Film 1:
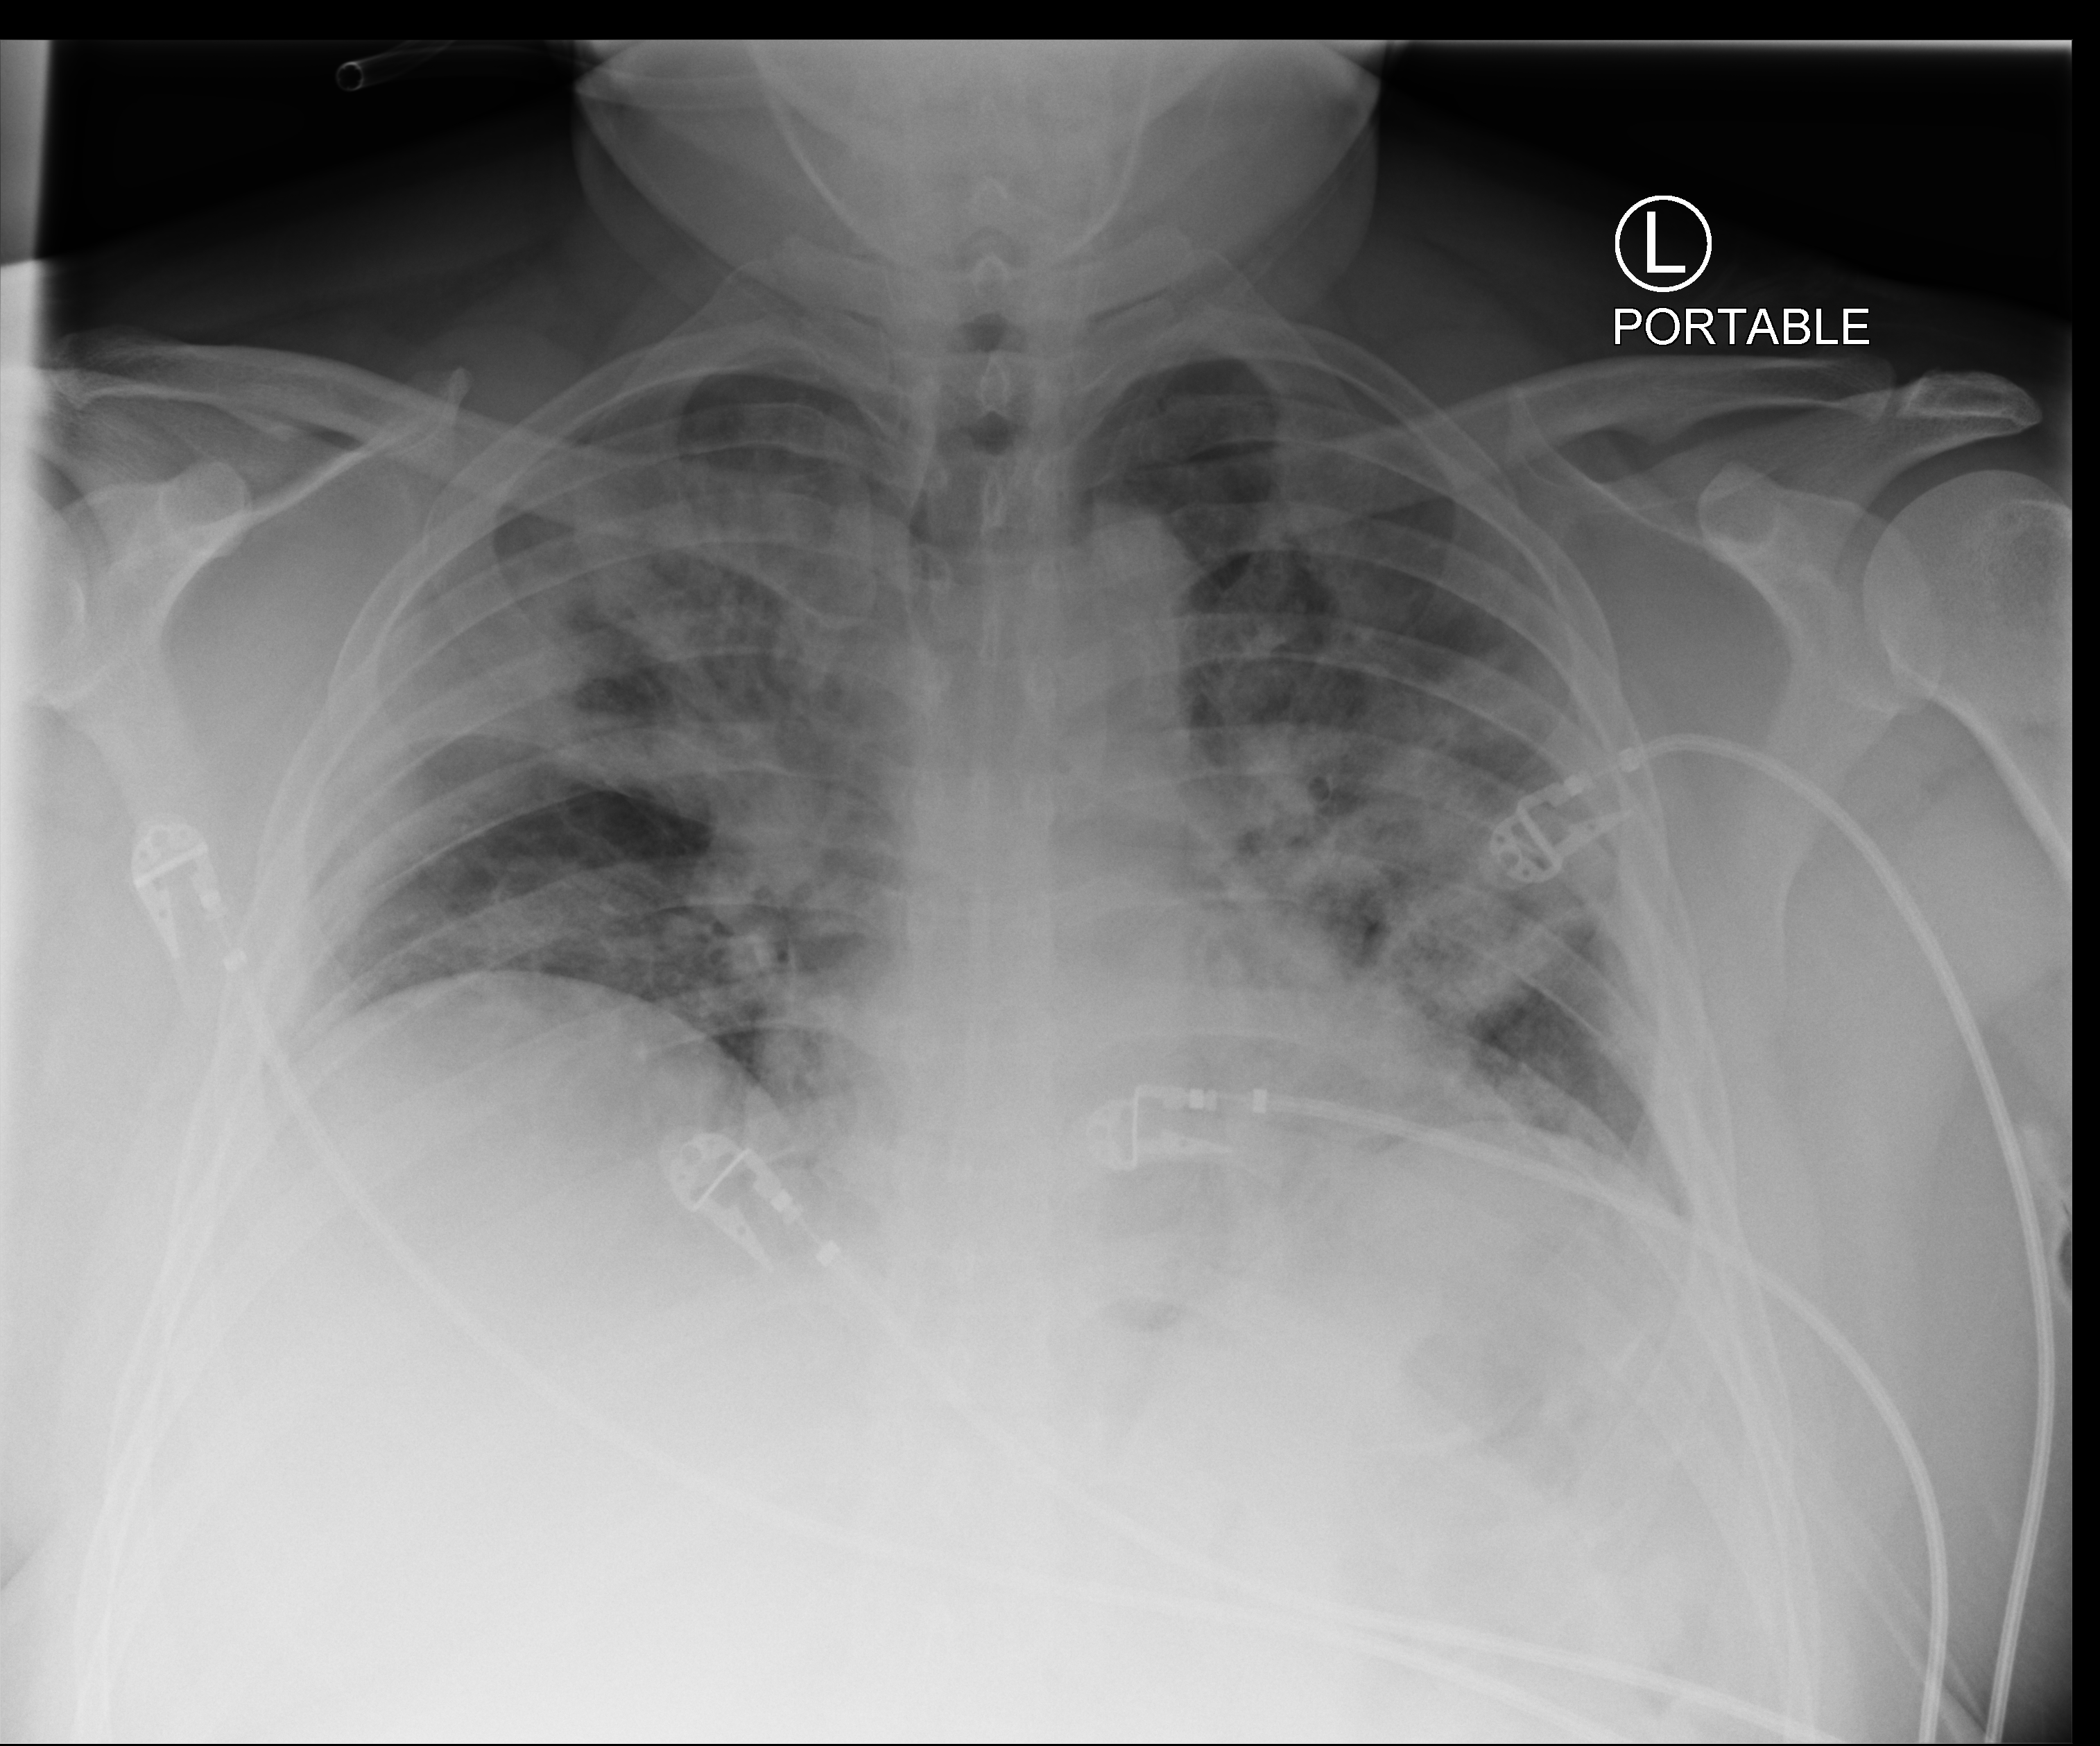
Frontal chest film.
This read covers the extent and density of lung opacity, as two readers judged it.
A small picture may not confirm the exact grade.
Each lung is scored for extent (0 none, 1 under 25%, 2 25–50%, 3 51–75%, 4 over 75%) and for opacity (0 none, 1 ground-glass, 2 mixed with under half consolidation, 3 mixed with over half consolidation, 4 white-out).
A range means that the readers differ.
Right lung extent 3–4, opacity 2–3; left lung extent 3–4, opacity 2–3. Mean totals: extent 7 of 8, opacity 5 of 8.
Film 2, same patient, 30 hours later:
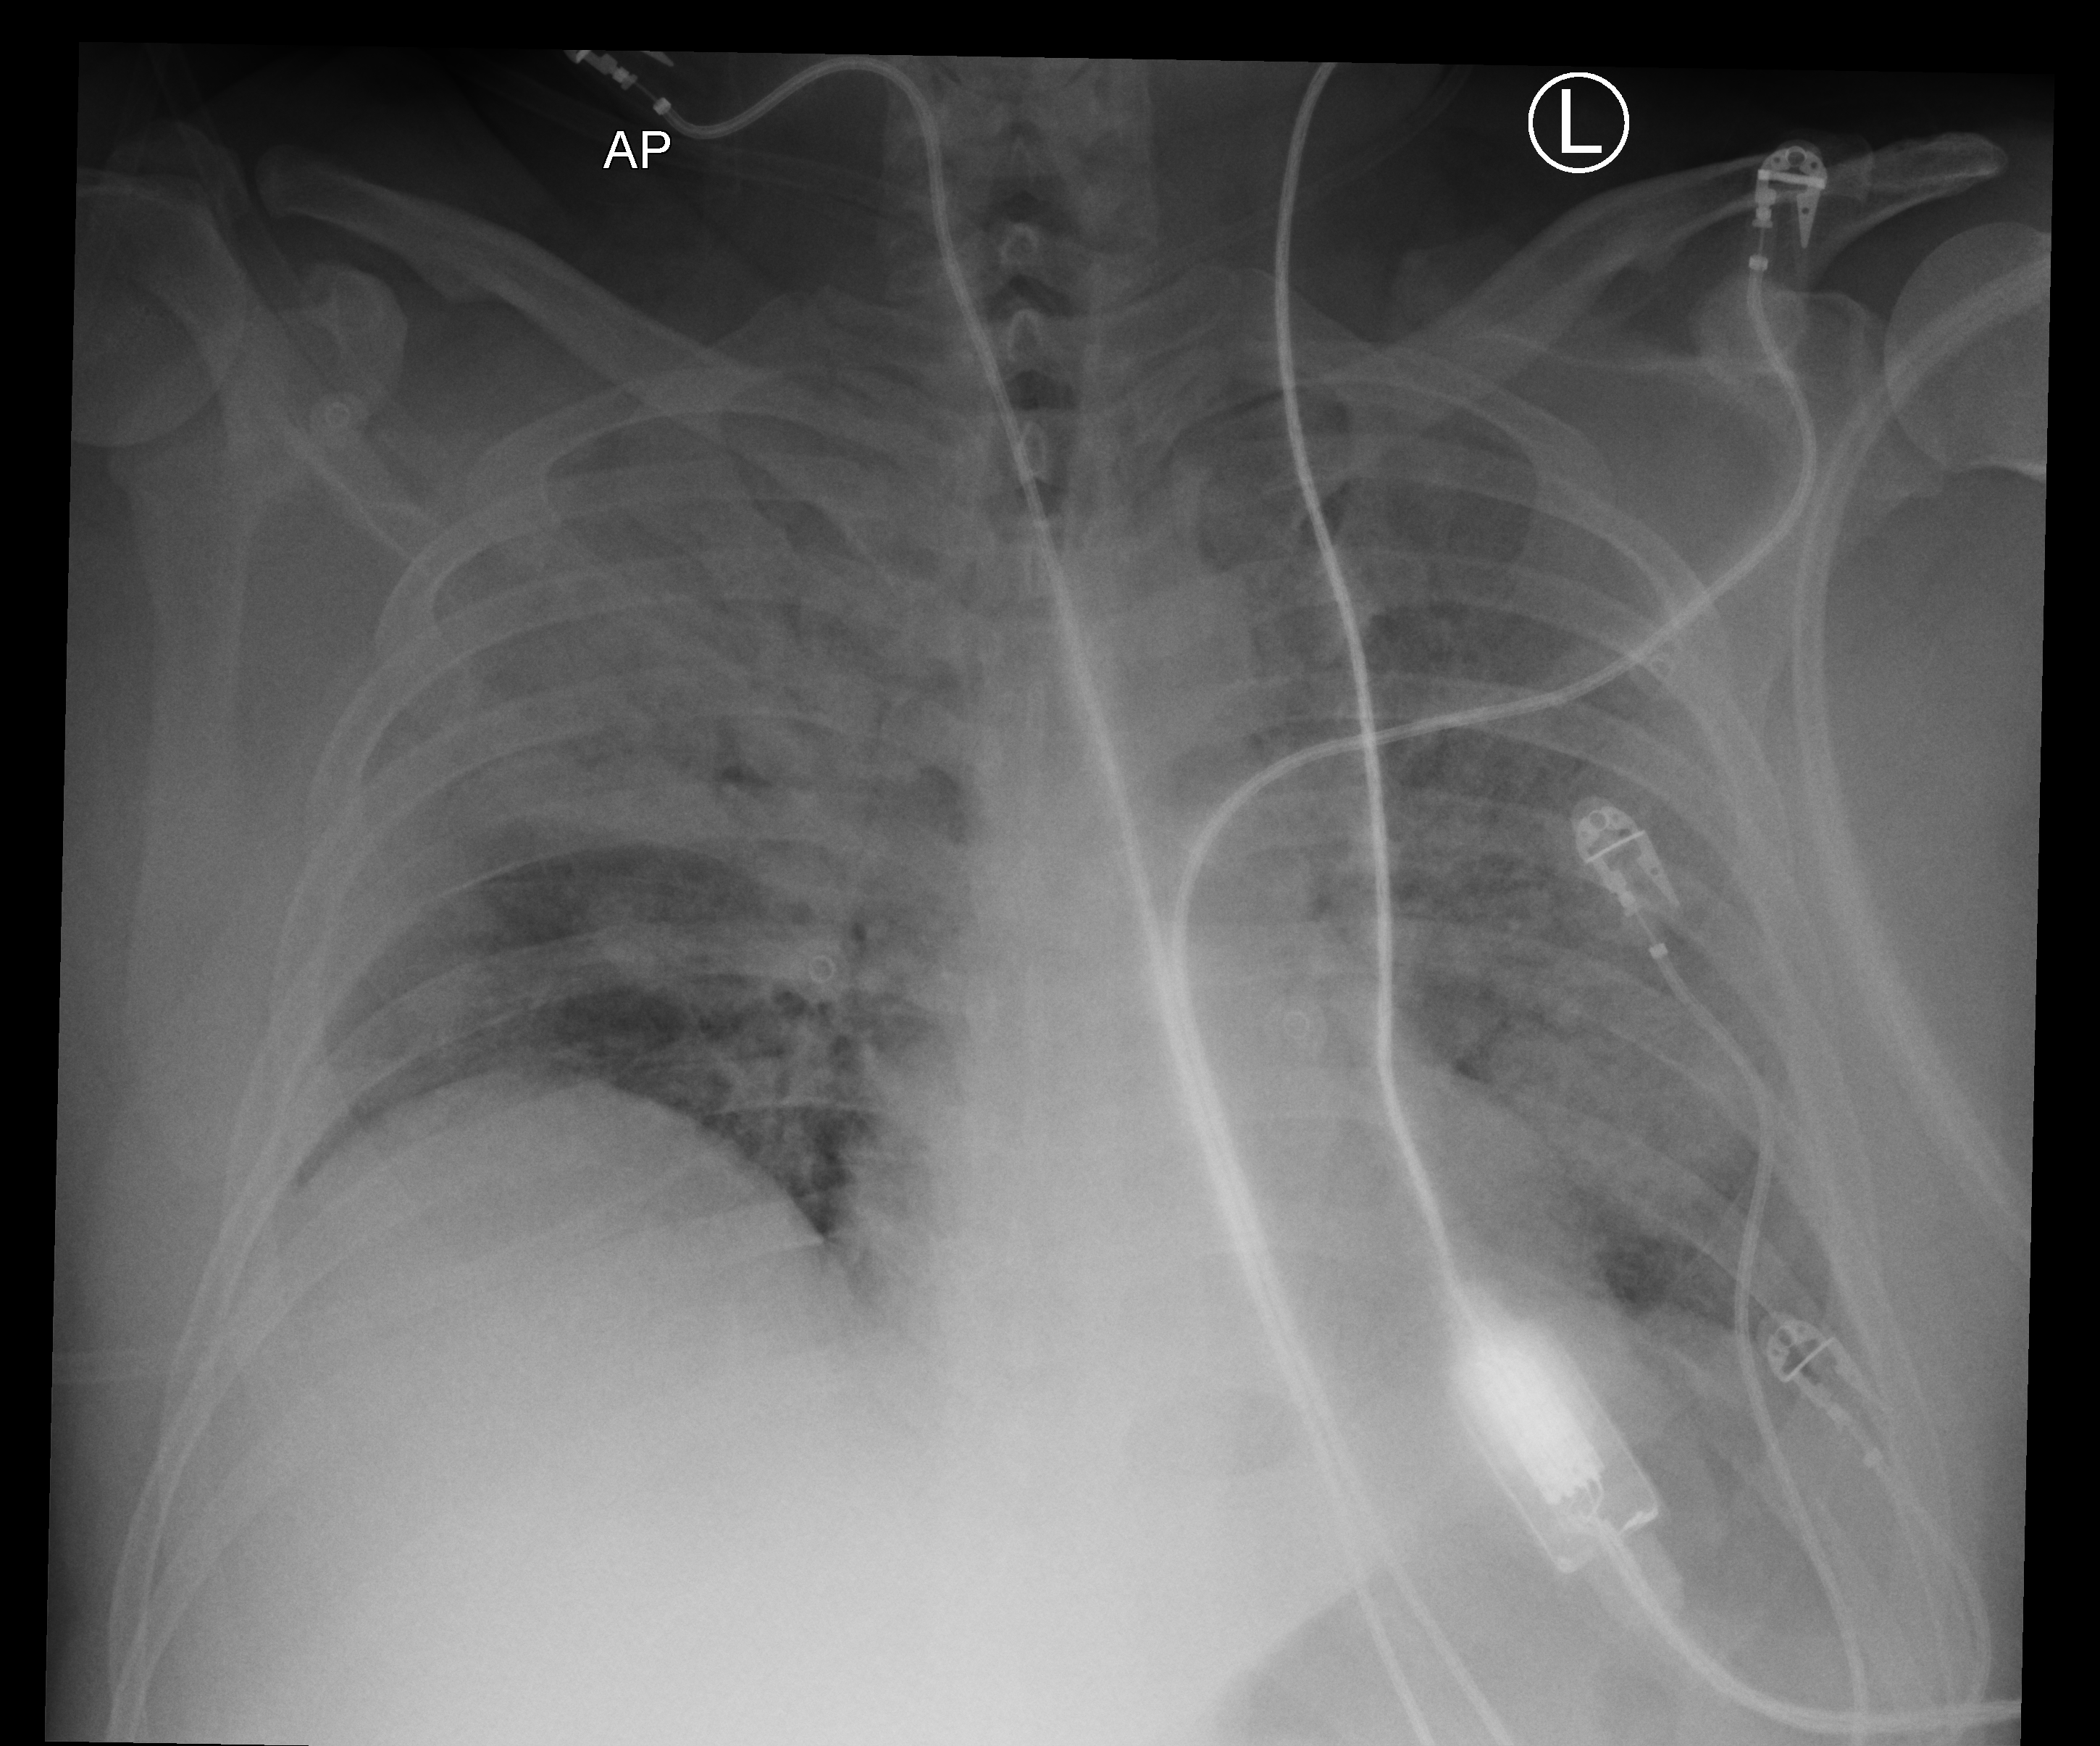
Right lung extent 4, opacity 3–4; left lung extent 4, opacity 3–4. Mean totals: extent 8 of 8, opacity 7 of 8.
From the first film to the last, mean total extent rose from 7 to 8 of 8.